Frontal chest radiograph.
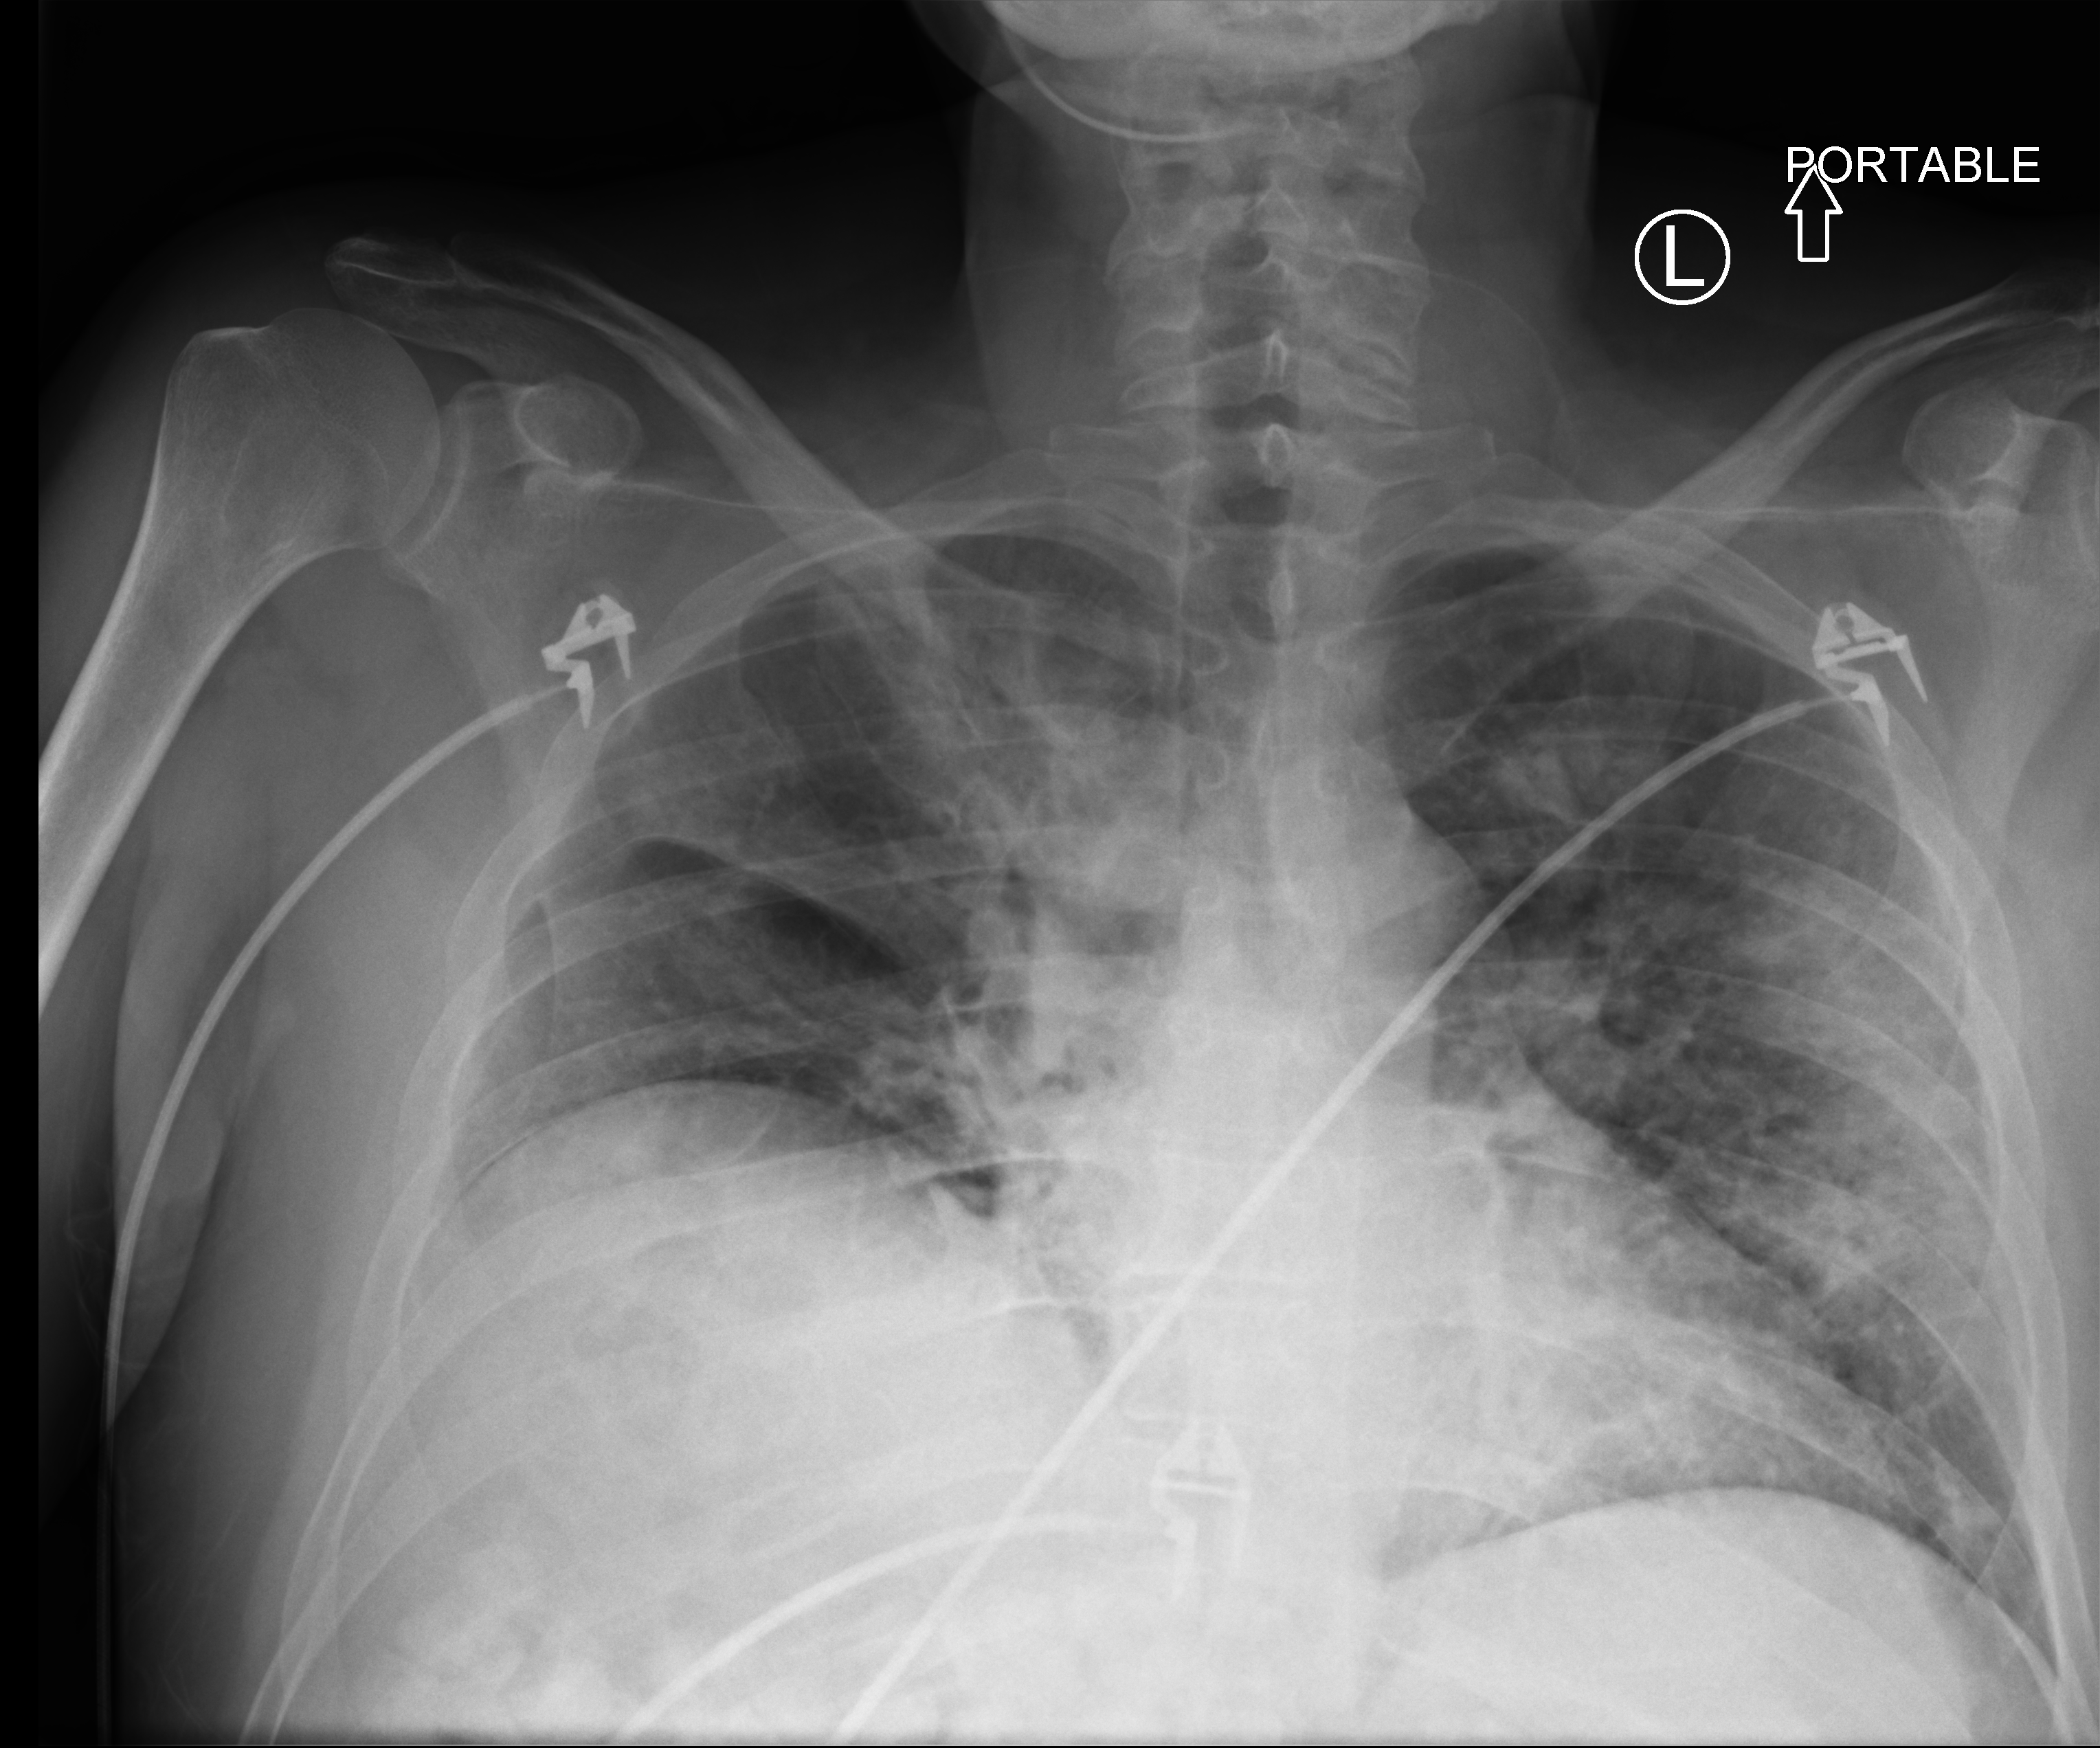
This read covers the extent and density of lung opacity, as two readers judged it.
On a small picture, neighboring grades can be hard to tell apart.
Right lung: mixed opacity, mostly ground-glass, involving over 75%. Left lung: mixed opacity, mostly ground-glass, involving over 75%.